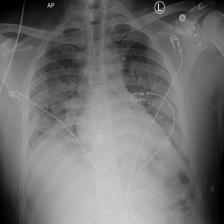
Chest X-ray, frontal view.
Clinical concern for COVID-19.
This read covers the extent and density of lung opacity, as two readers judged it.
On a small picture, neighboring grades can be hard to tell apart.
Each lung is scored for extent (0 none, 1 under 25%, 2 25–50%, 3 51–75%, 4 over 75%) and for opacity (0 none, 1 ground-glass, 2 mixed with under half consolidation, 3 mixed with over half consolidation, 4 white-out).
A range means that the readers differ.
Right lung extent 3, opacity 2; left lung extent 3, opacity 2. Mean totals: extent 6 of 8, opacity 4 of 8.